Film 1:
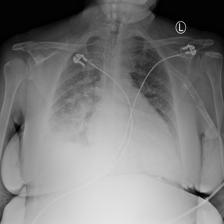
Frontal chest radiograph.
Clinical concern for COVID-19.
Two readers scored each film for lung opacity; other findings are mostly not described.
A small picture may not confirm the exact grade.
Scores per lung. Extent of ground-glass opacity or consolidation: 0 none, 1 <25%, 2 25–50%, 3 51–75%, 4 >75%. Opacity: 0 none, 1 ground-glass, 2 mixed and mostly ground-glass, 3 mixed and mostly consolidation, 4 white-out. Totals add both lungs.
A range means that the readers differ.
Right lung extent 3–4, opacity 2; left lung extent 2, opacity 2. Mean totals: extent 5.5 of 8, opacity 4 of 8.
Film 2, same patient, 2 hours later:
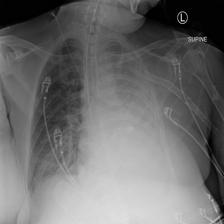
Right lung extent 2, opacity 1–2; left lung extent 4, opacity 3. Mean totals: extent 6 of 8, opacity 4.5 of 8.
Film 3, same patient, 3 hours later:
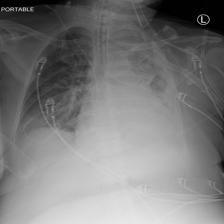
Right lung extent 2, opacity 1–2; left lung extent 4, opacity 2–3. Mean totals: extent 6 of 8, opacity 4 of 8.
Mean total extent rose from 5.5 of 8 on the first film to 6 on the last.